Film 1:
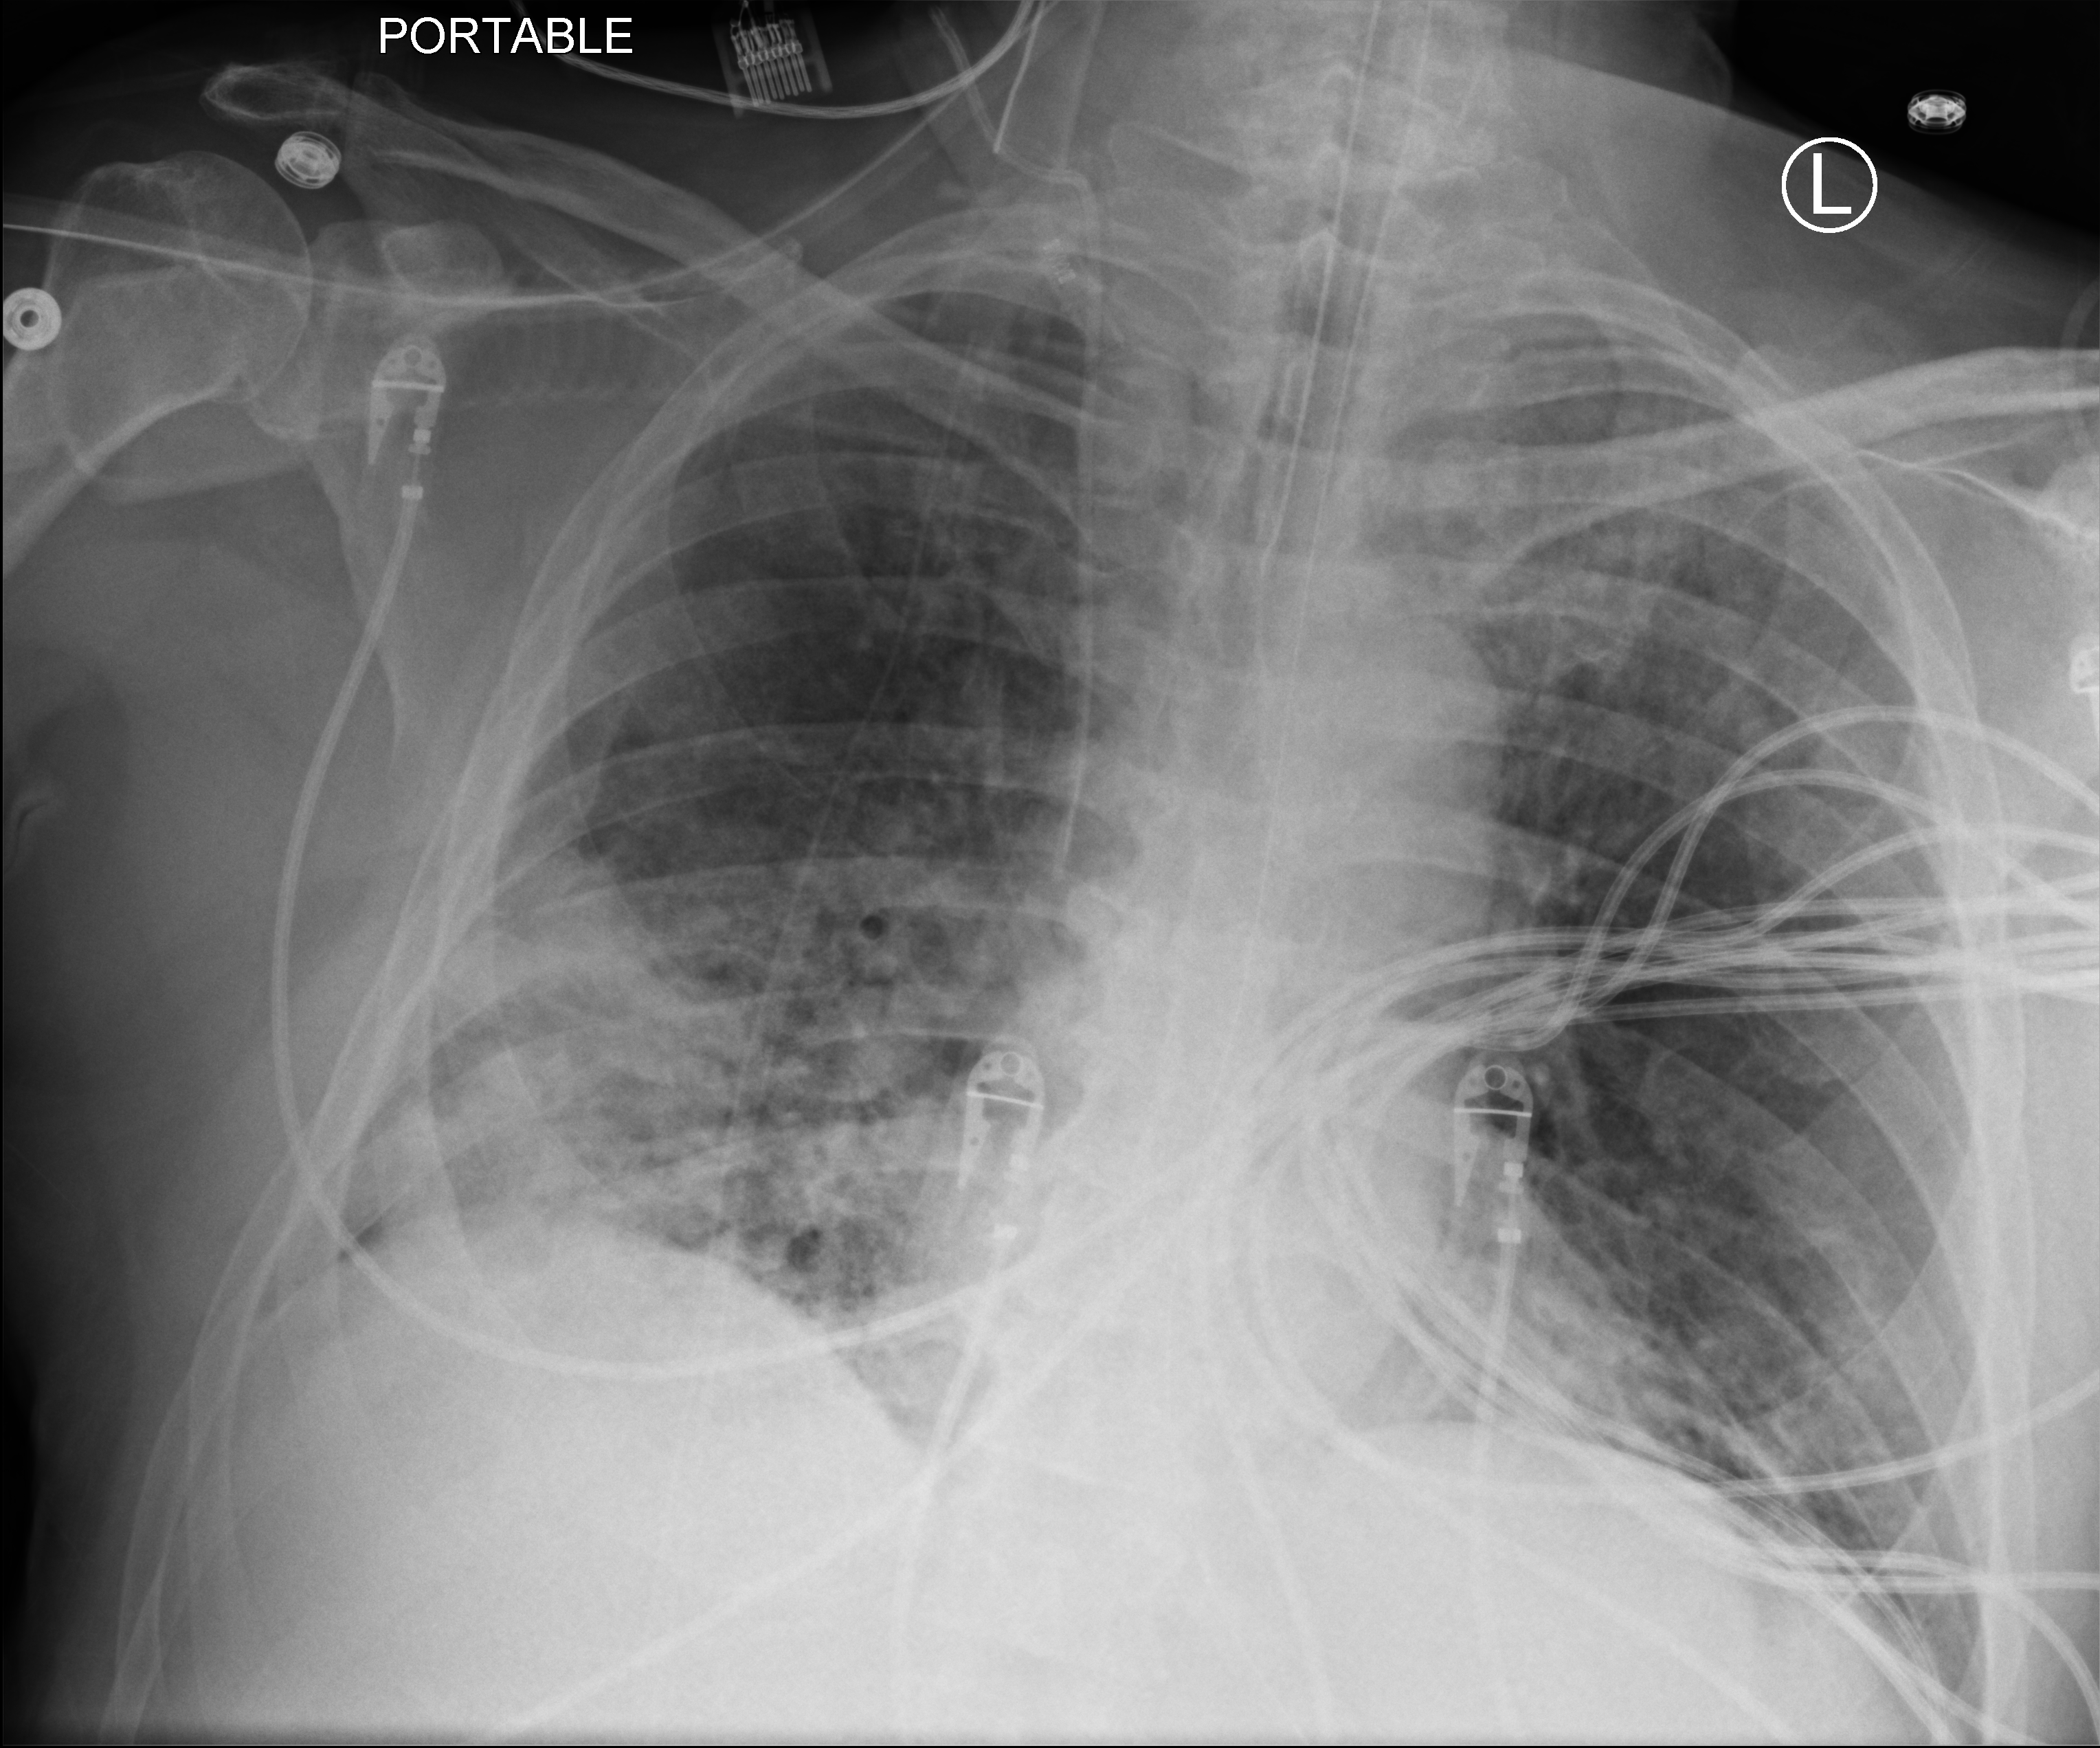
Frontal chest radiograph.
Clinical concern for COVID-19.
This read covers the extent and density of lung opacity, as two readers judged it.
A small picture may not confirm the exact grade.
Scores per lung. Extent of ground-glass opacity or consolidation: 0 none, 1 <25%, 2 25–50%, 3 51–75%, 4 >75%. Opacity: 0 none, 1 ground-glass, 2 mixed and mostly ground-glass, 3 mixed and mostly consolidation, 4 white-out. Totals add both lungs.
Reader 1: extent right 3, left 3 (total 6); opacity right 2, left 2 (total 4).
Reader 2: extent right 4, left 4 (total 8); opacity right 2, left 2 (total 4).
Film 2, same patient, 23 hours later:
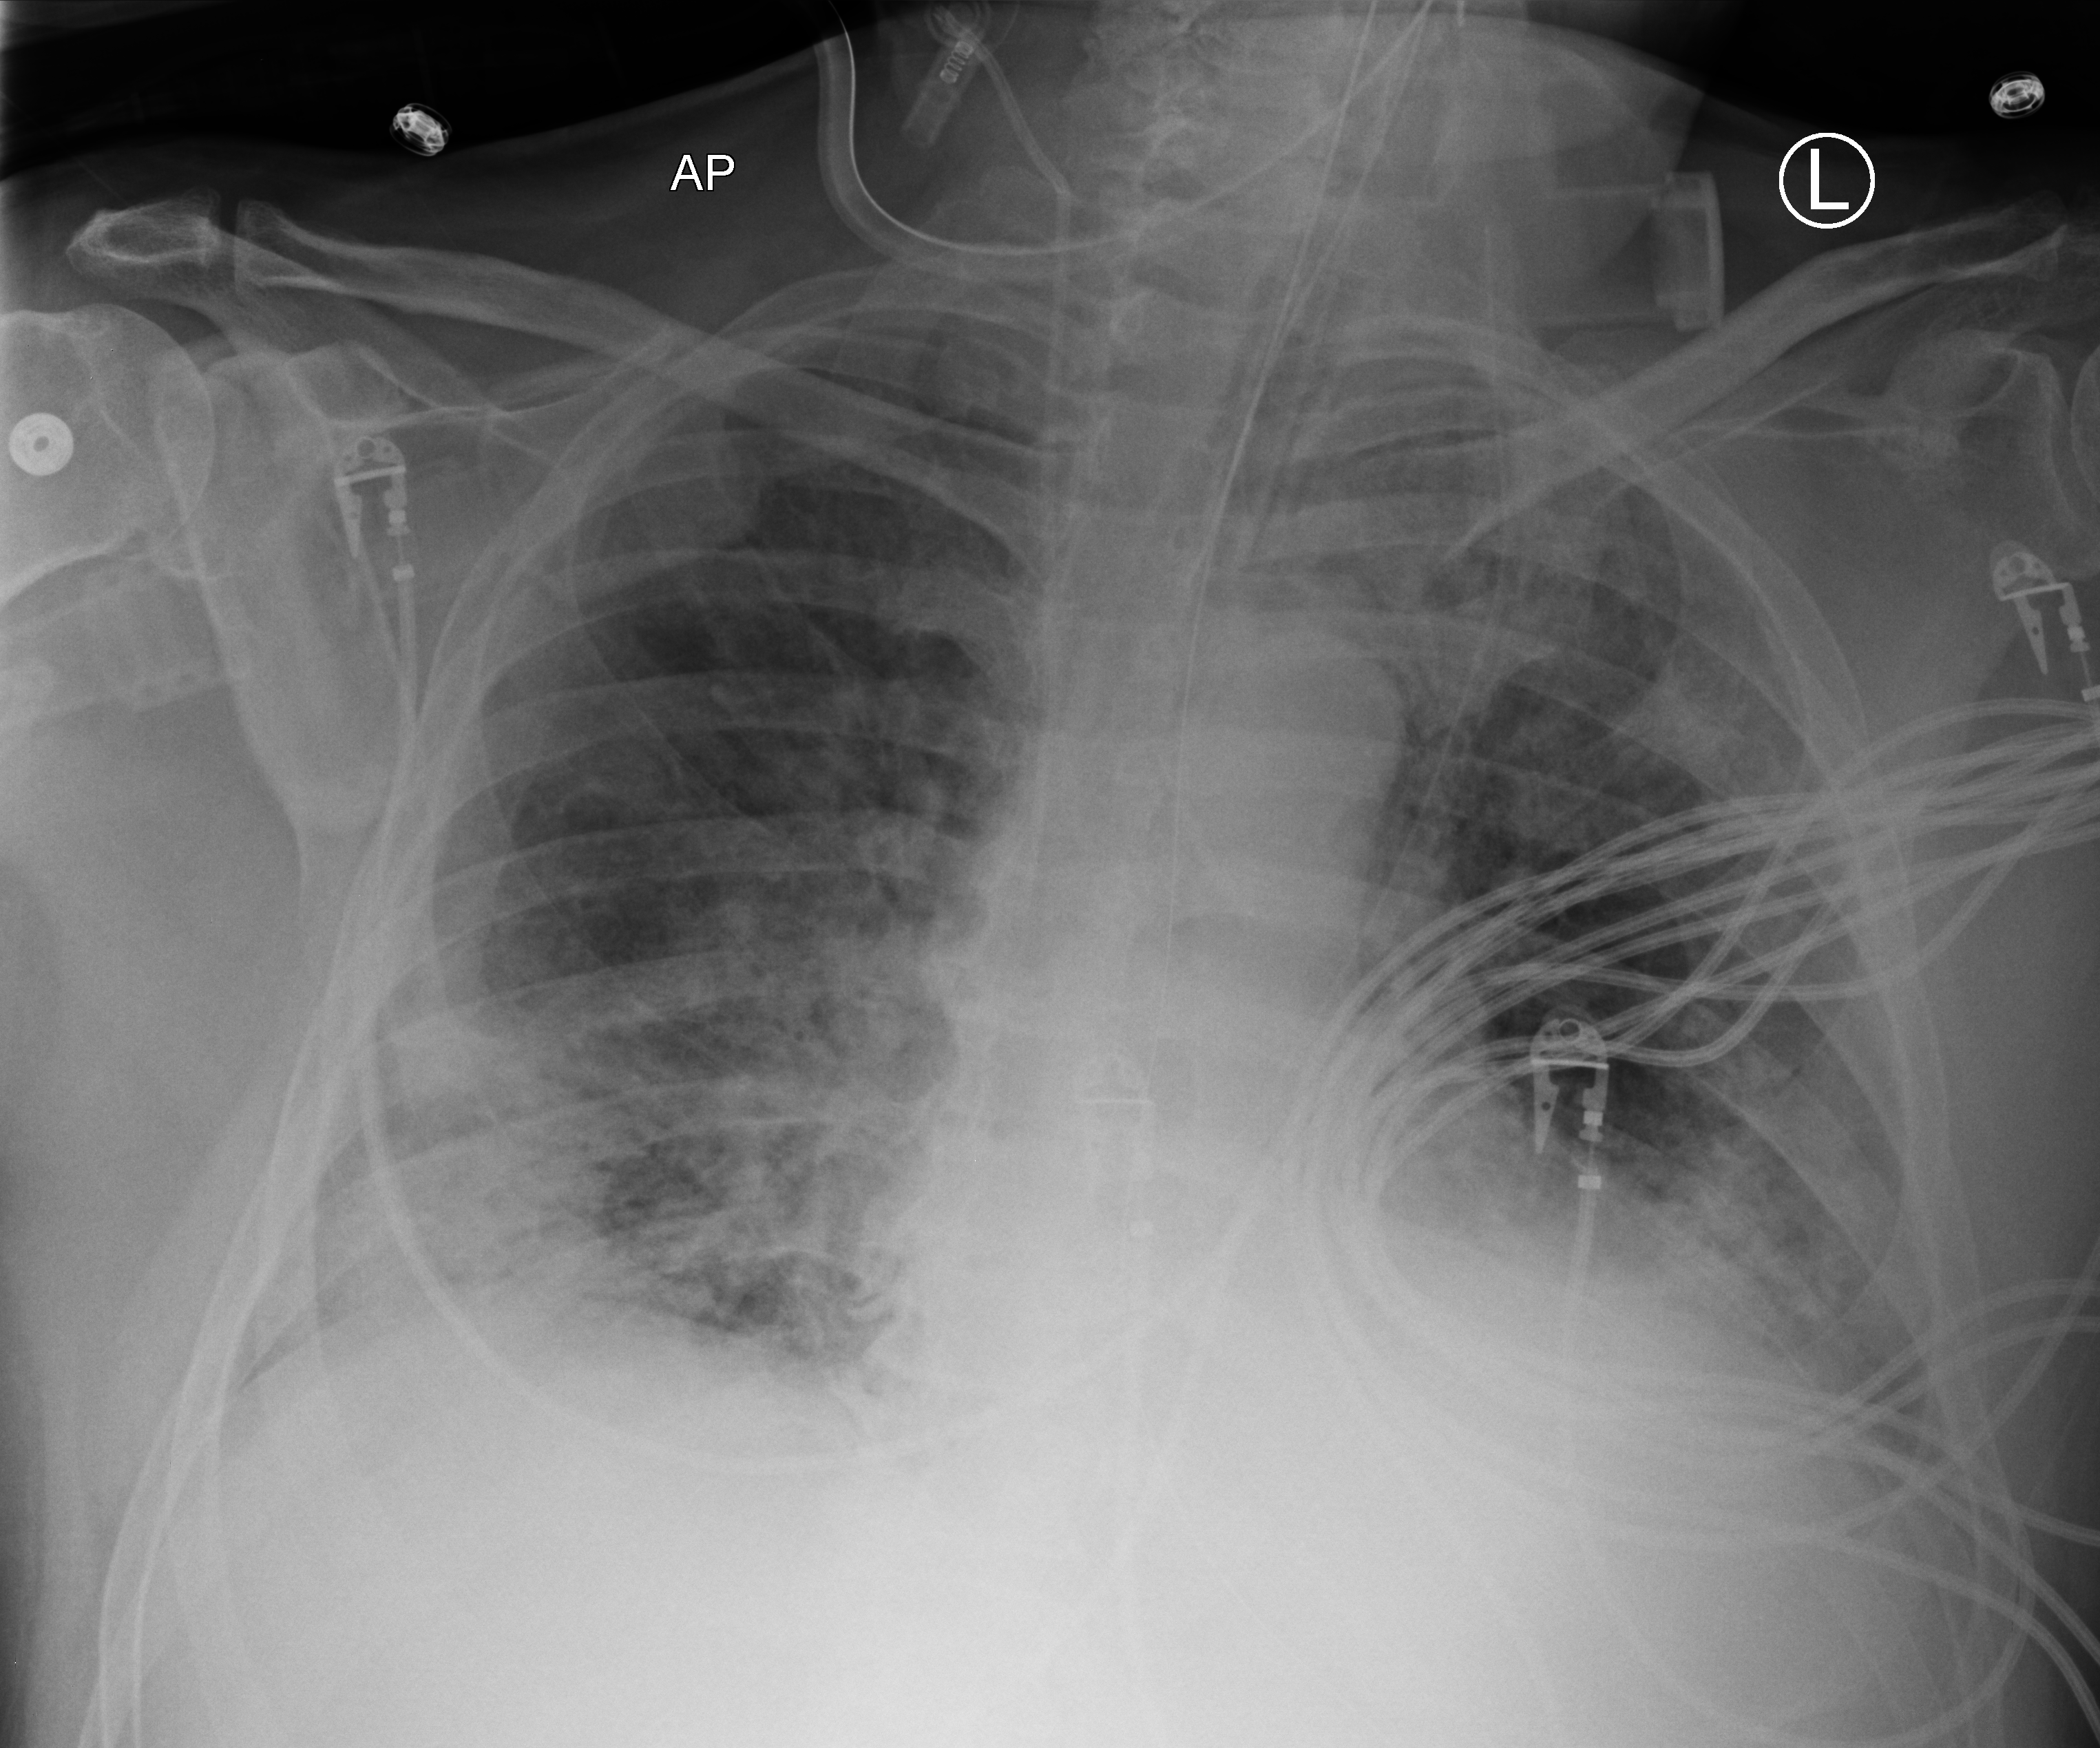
Reader 1: extent right 4, left 3 (total 7); opacity right 2, left 2 (total 4).
Reader 2: extent right 3, left 4 (total 7); opacity right 2, left 2 (total 4).
Mean total extent is 7 of 8 on both the first and the last film.